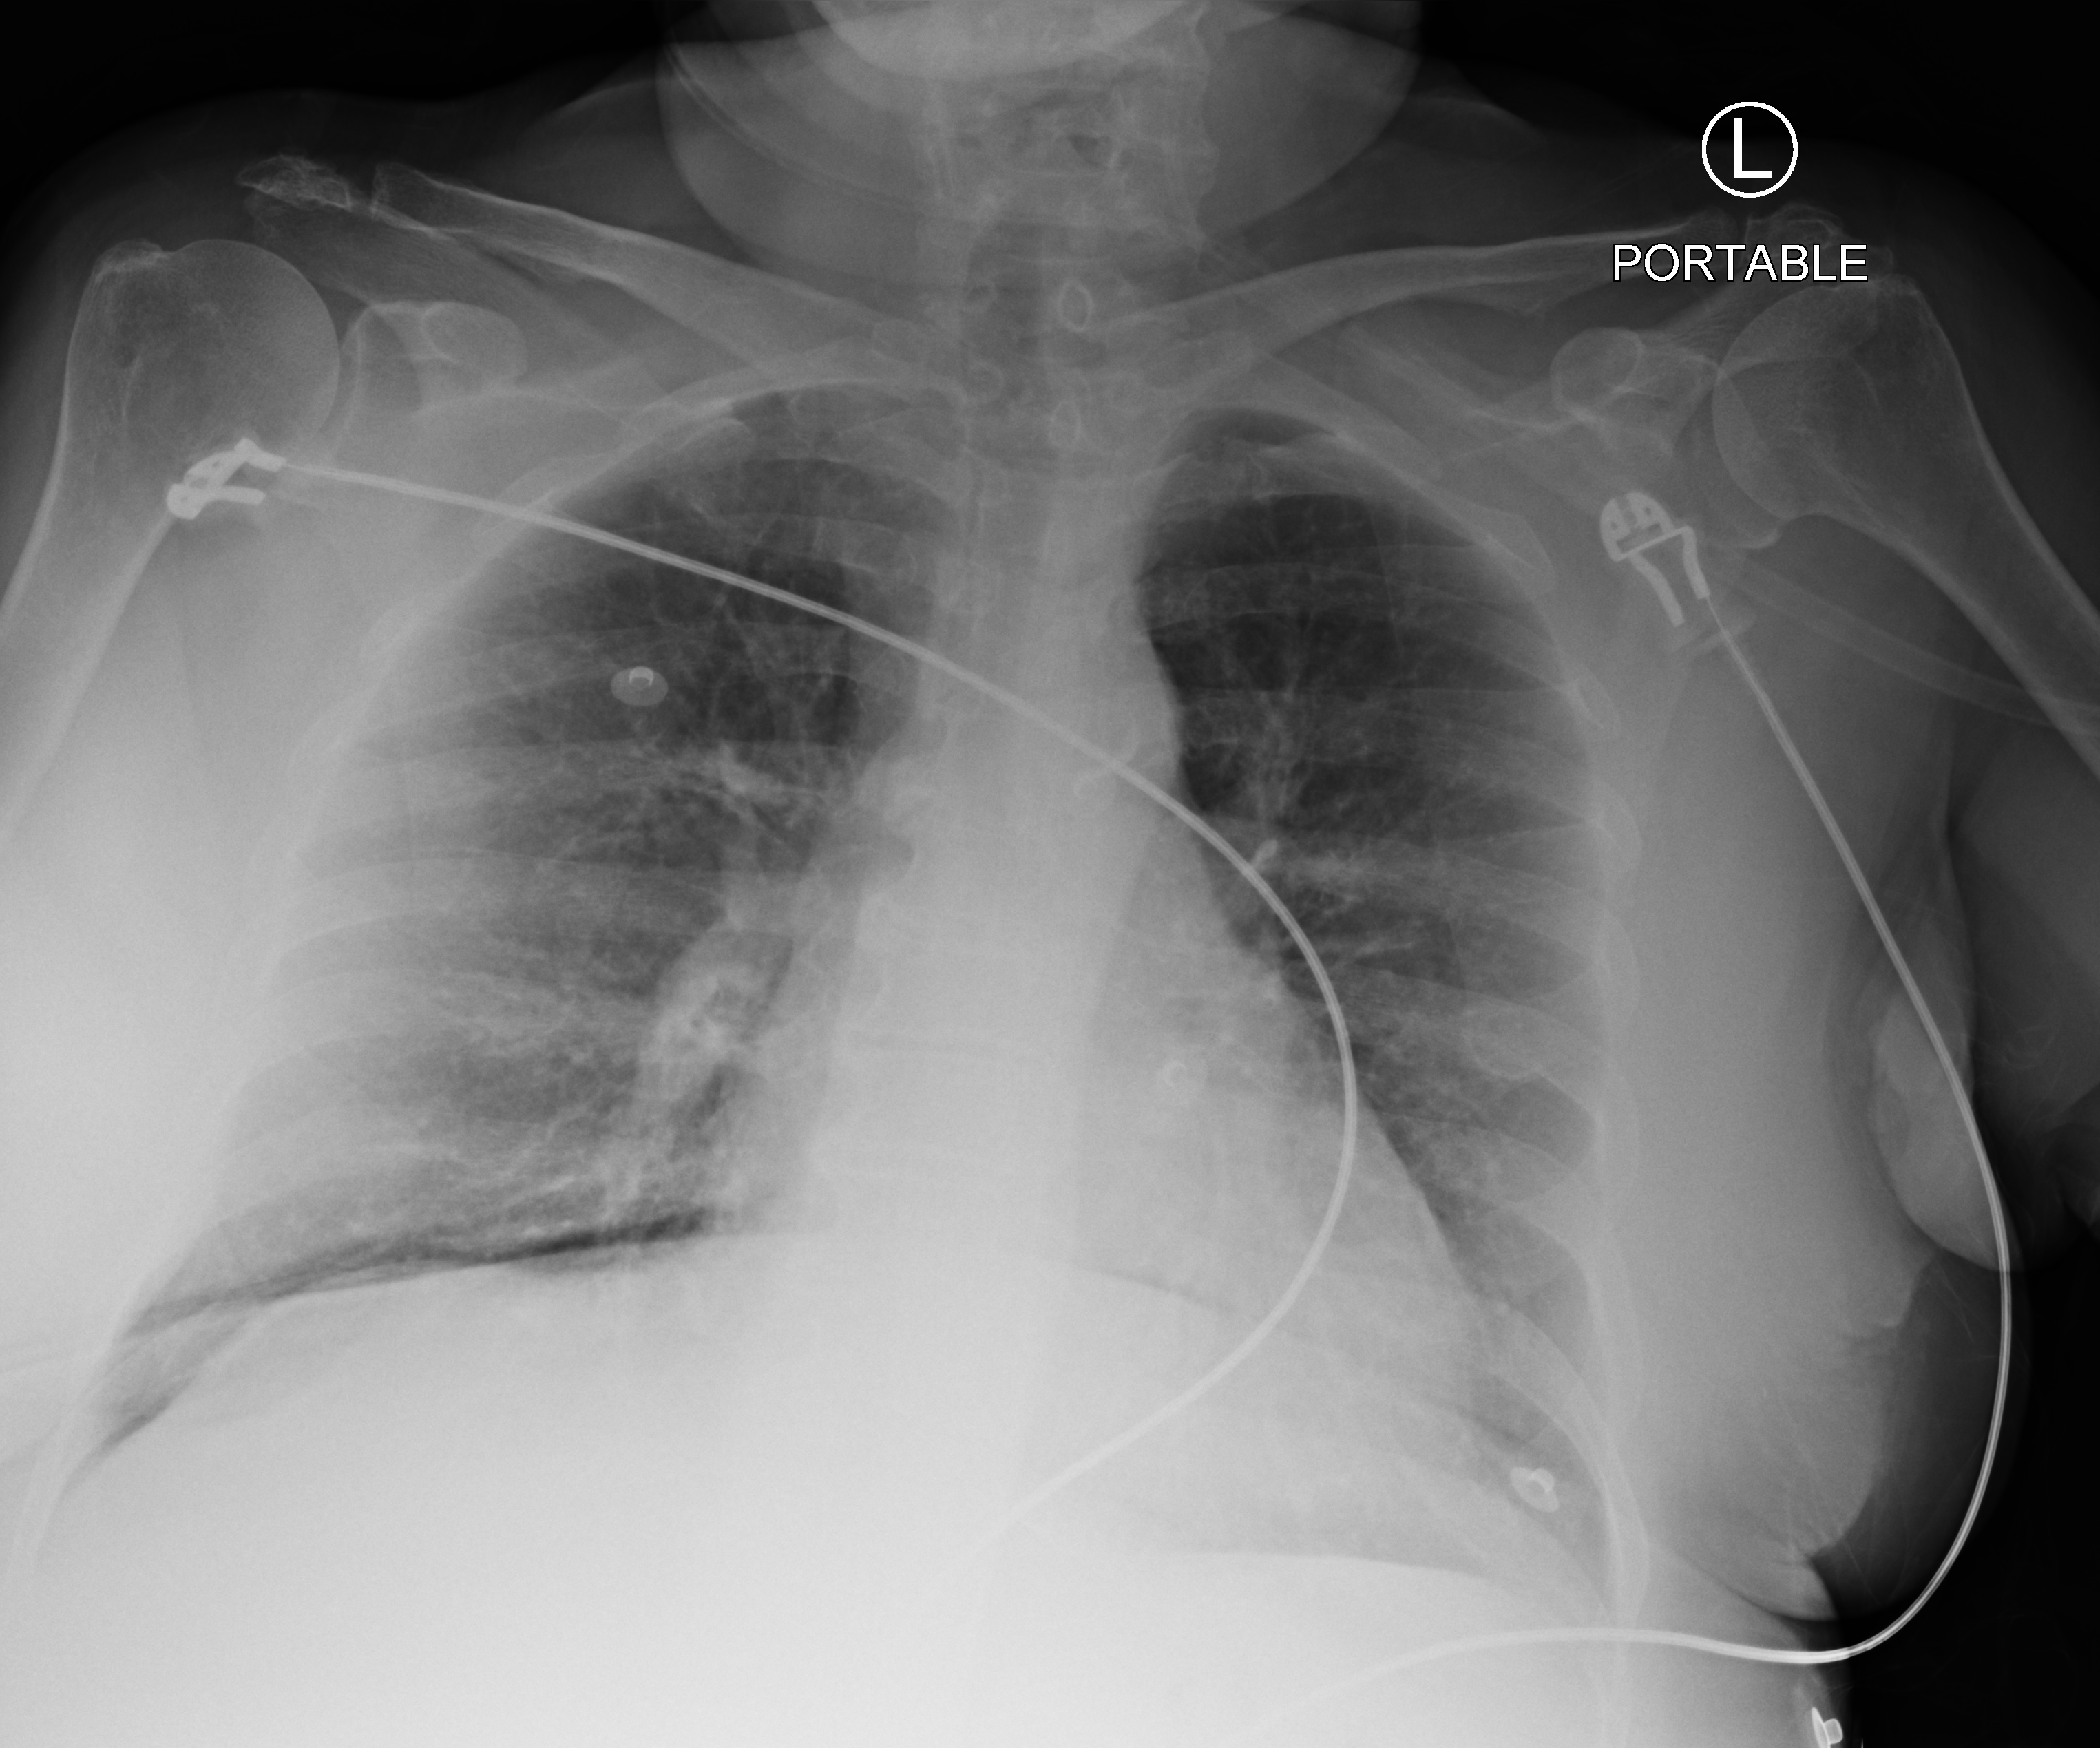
Frontal chest film.
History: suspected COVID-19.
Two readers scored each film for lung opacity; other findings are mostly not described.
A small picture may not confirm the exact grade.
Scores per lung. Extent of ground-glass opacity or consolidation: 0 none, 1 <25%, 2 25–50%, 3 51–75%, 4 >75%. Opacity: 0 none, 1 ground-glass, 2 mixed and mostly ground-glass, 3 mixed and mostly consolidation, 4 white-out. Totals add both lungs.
{"reads": [{"right_extent": 0, "right_opacity": 0, "left_extent": 0, "left_opacity": 0}, {"right_extent": 0, "right_opacity": 0, "left_extent": 0, "left_opacity": 0}]}